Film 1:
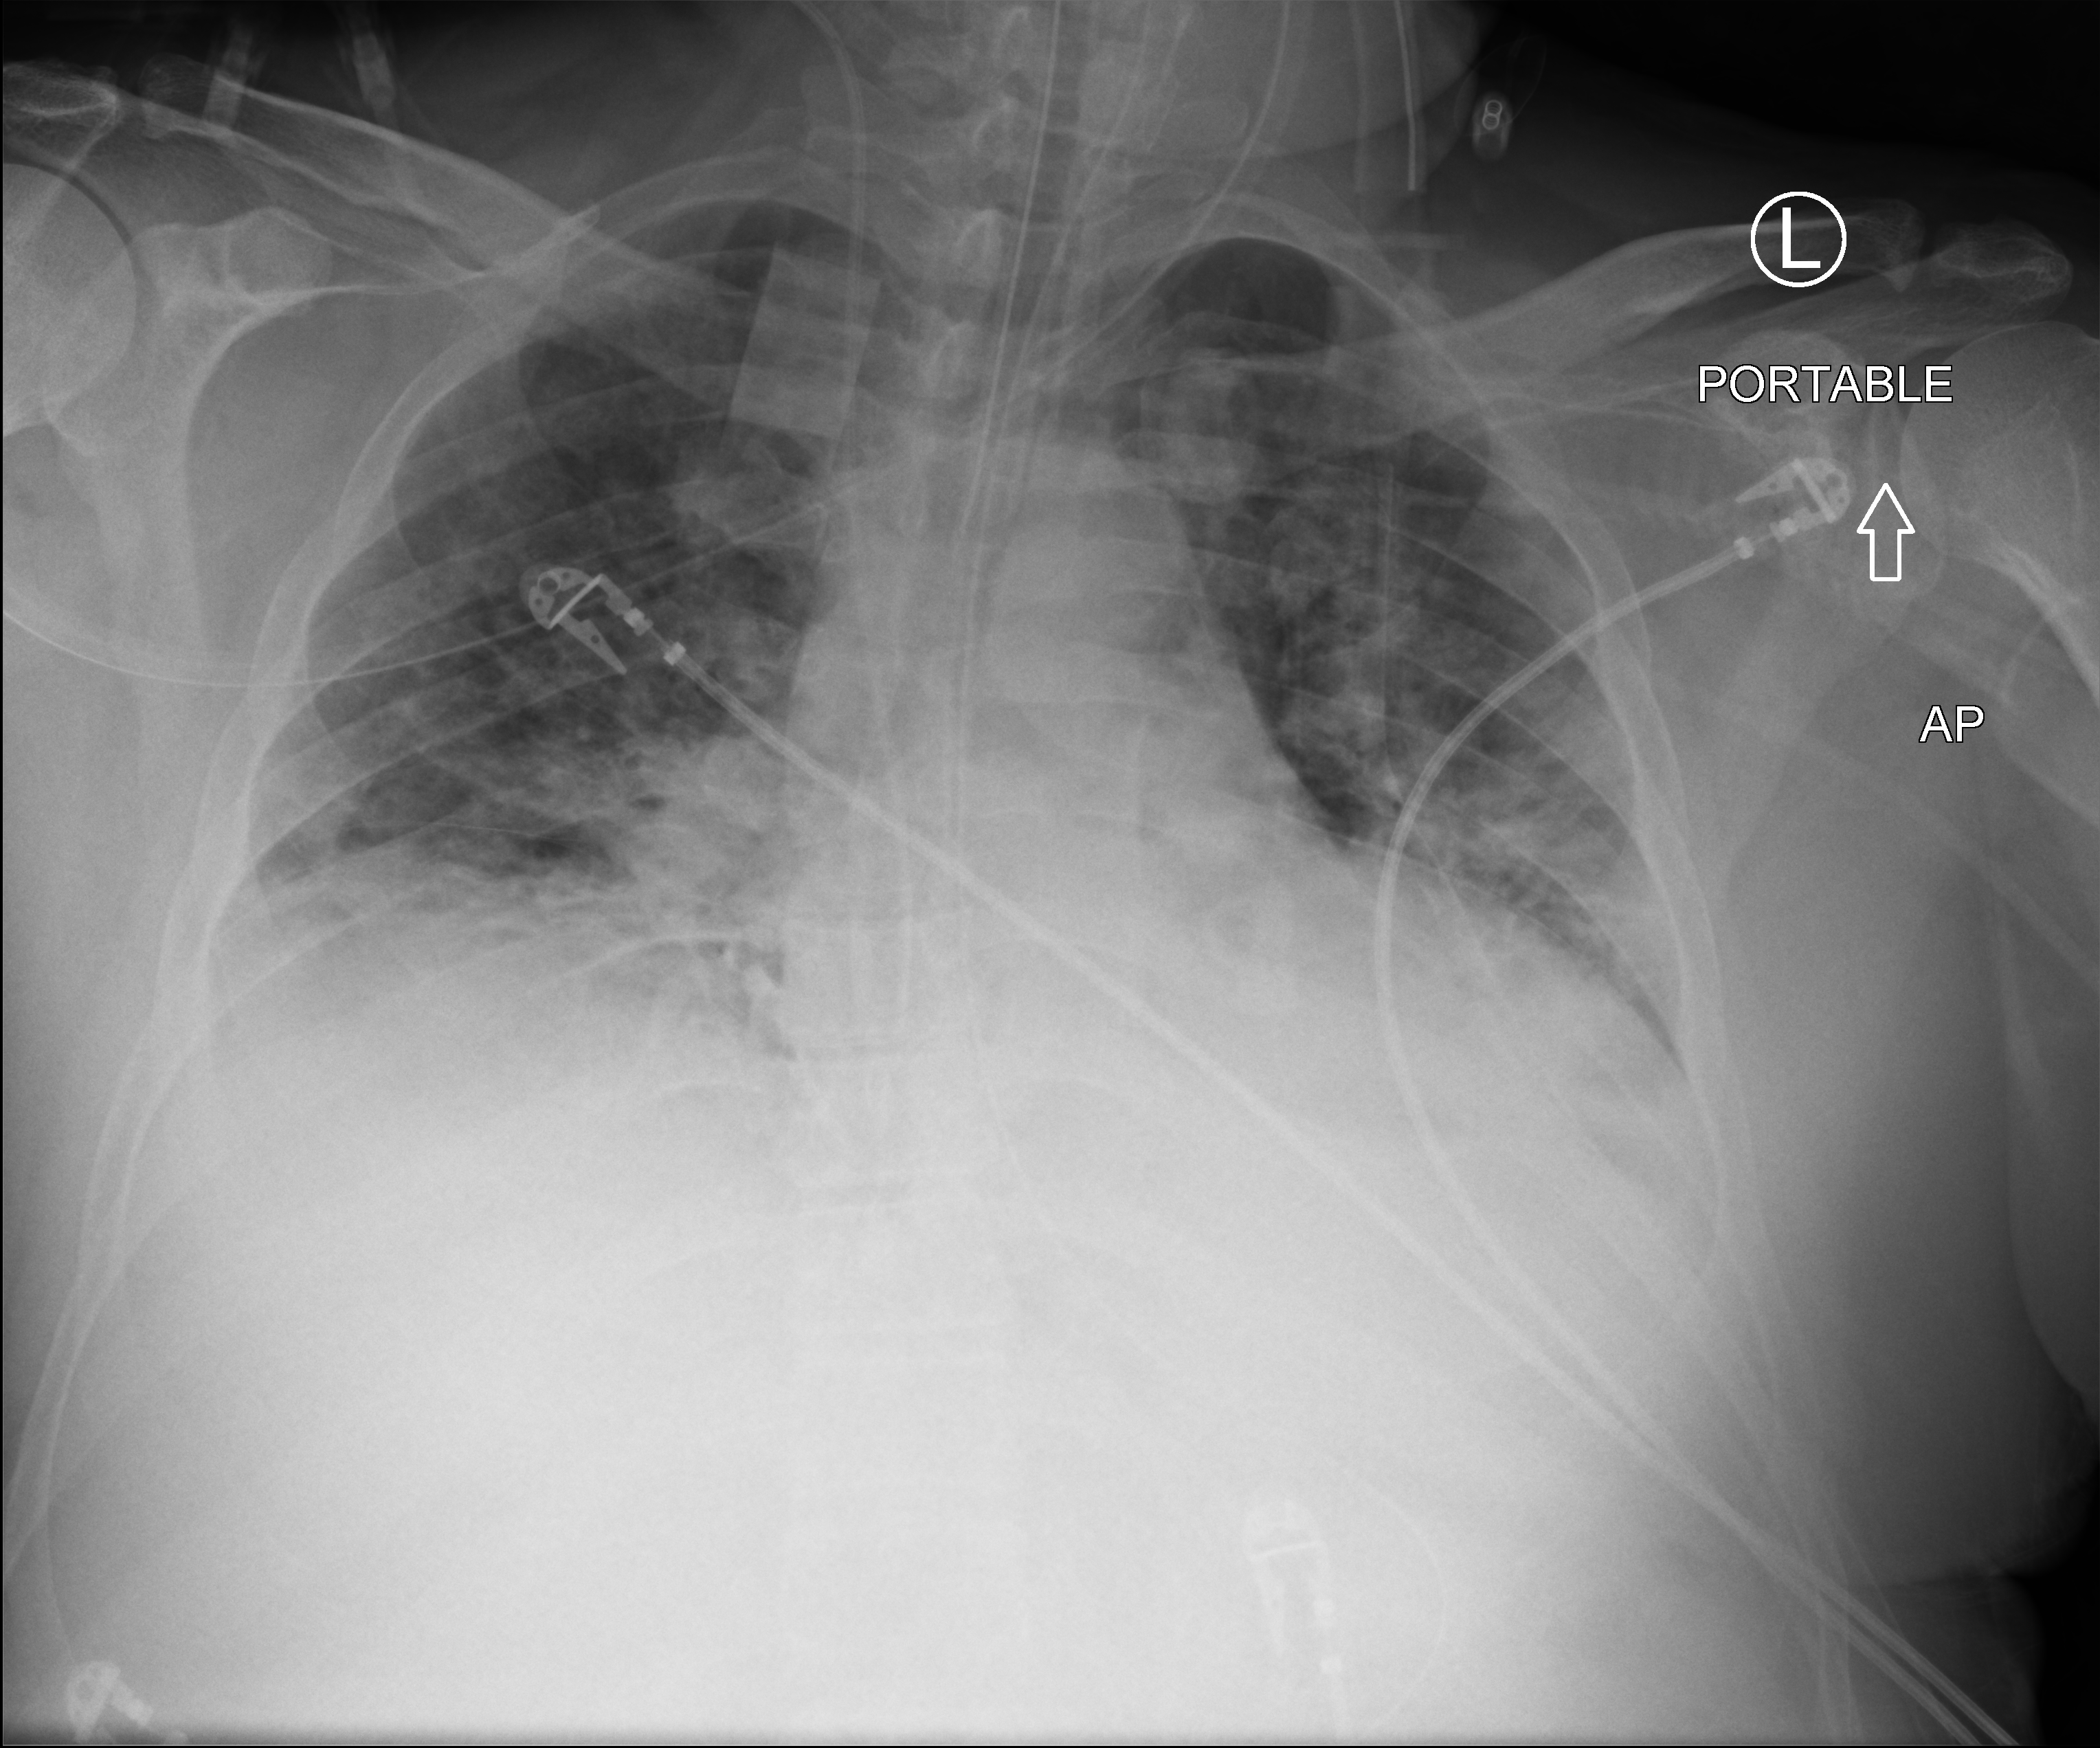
Frontal chest radiograph.
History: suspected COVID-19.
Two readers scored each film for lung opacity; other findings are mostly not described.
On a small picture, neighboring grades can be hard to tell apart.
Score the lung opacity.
Right lung: one reader saw mixed opacity, mostly ground-glass, involving 25–50%; the other saw ground-glass opacity, involving 25–50%. Left lung: mixed opacity, mostly ground-glass, involving 25–50%.
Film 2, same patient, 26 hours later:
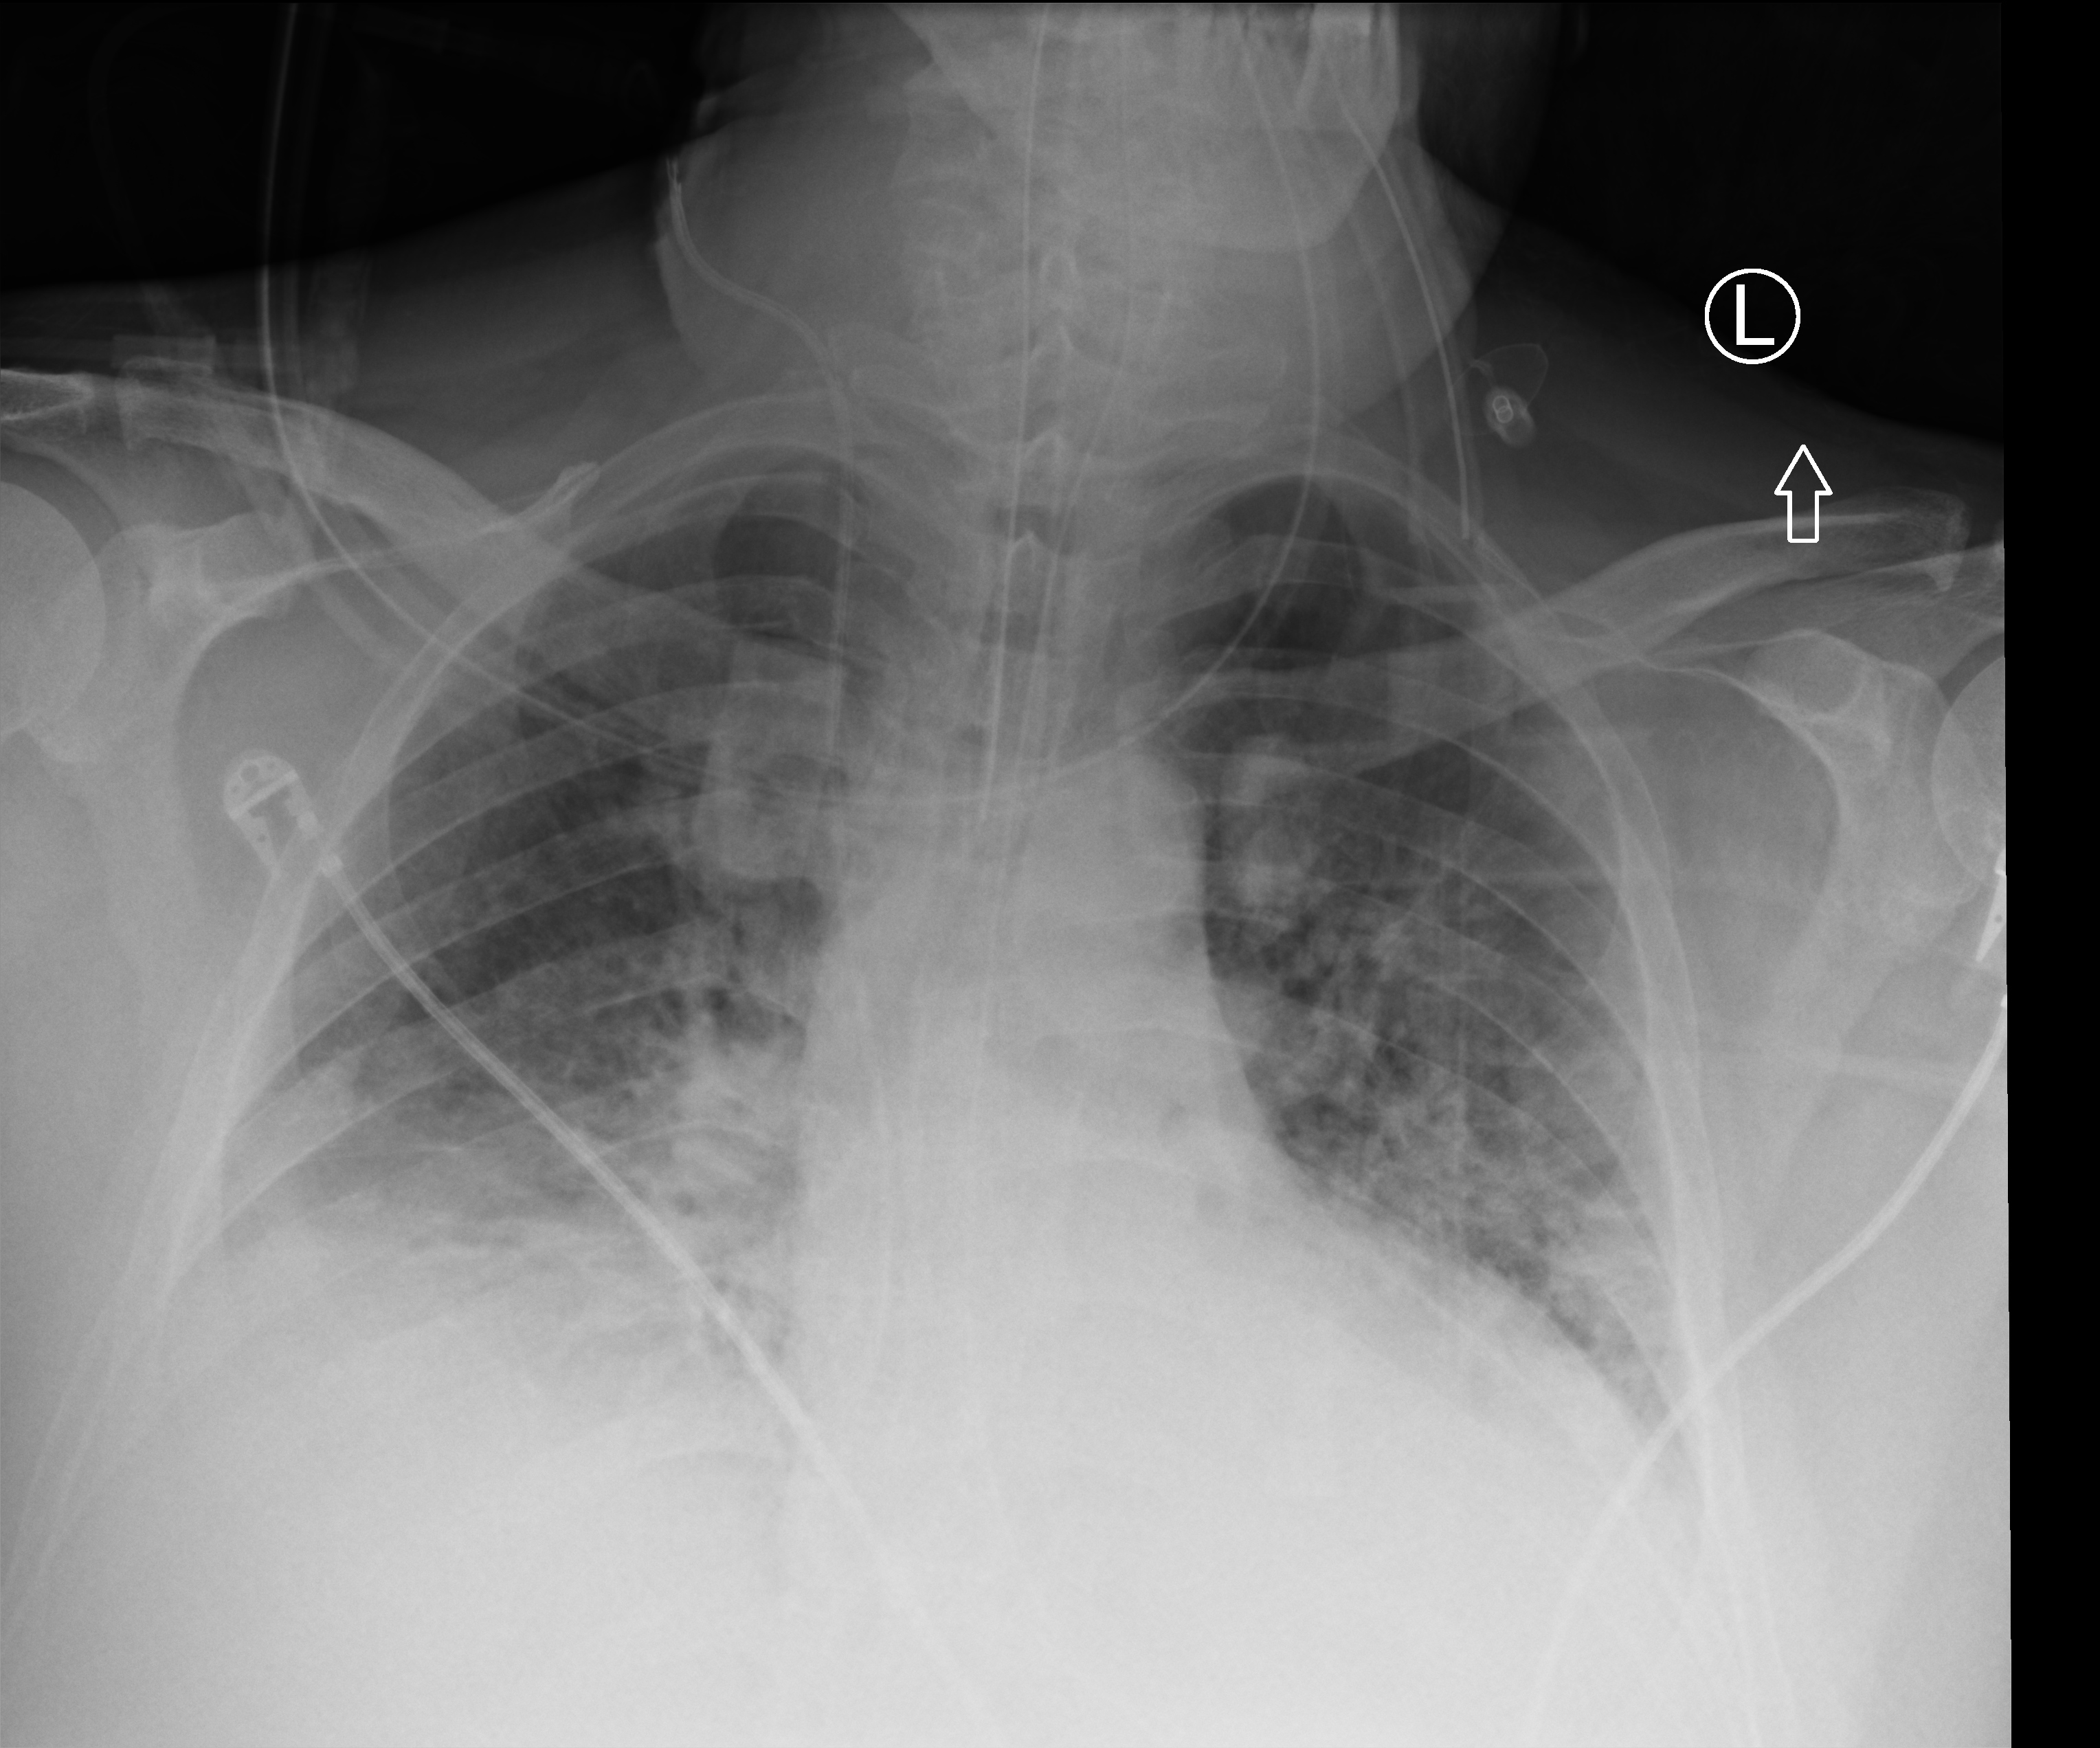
Right lung: ground-glass opacity, involving 25–50%. Left lung: one reader saw ground-glass opacity, involving 25–50%; the other saw mixed opacity, mostly ground-glass, involving 25–50%.
Mean total extent is 4 of 8 on both the first and the last film.